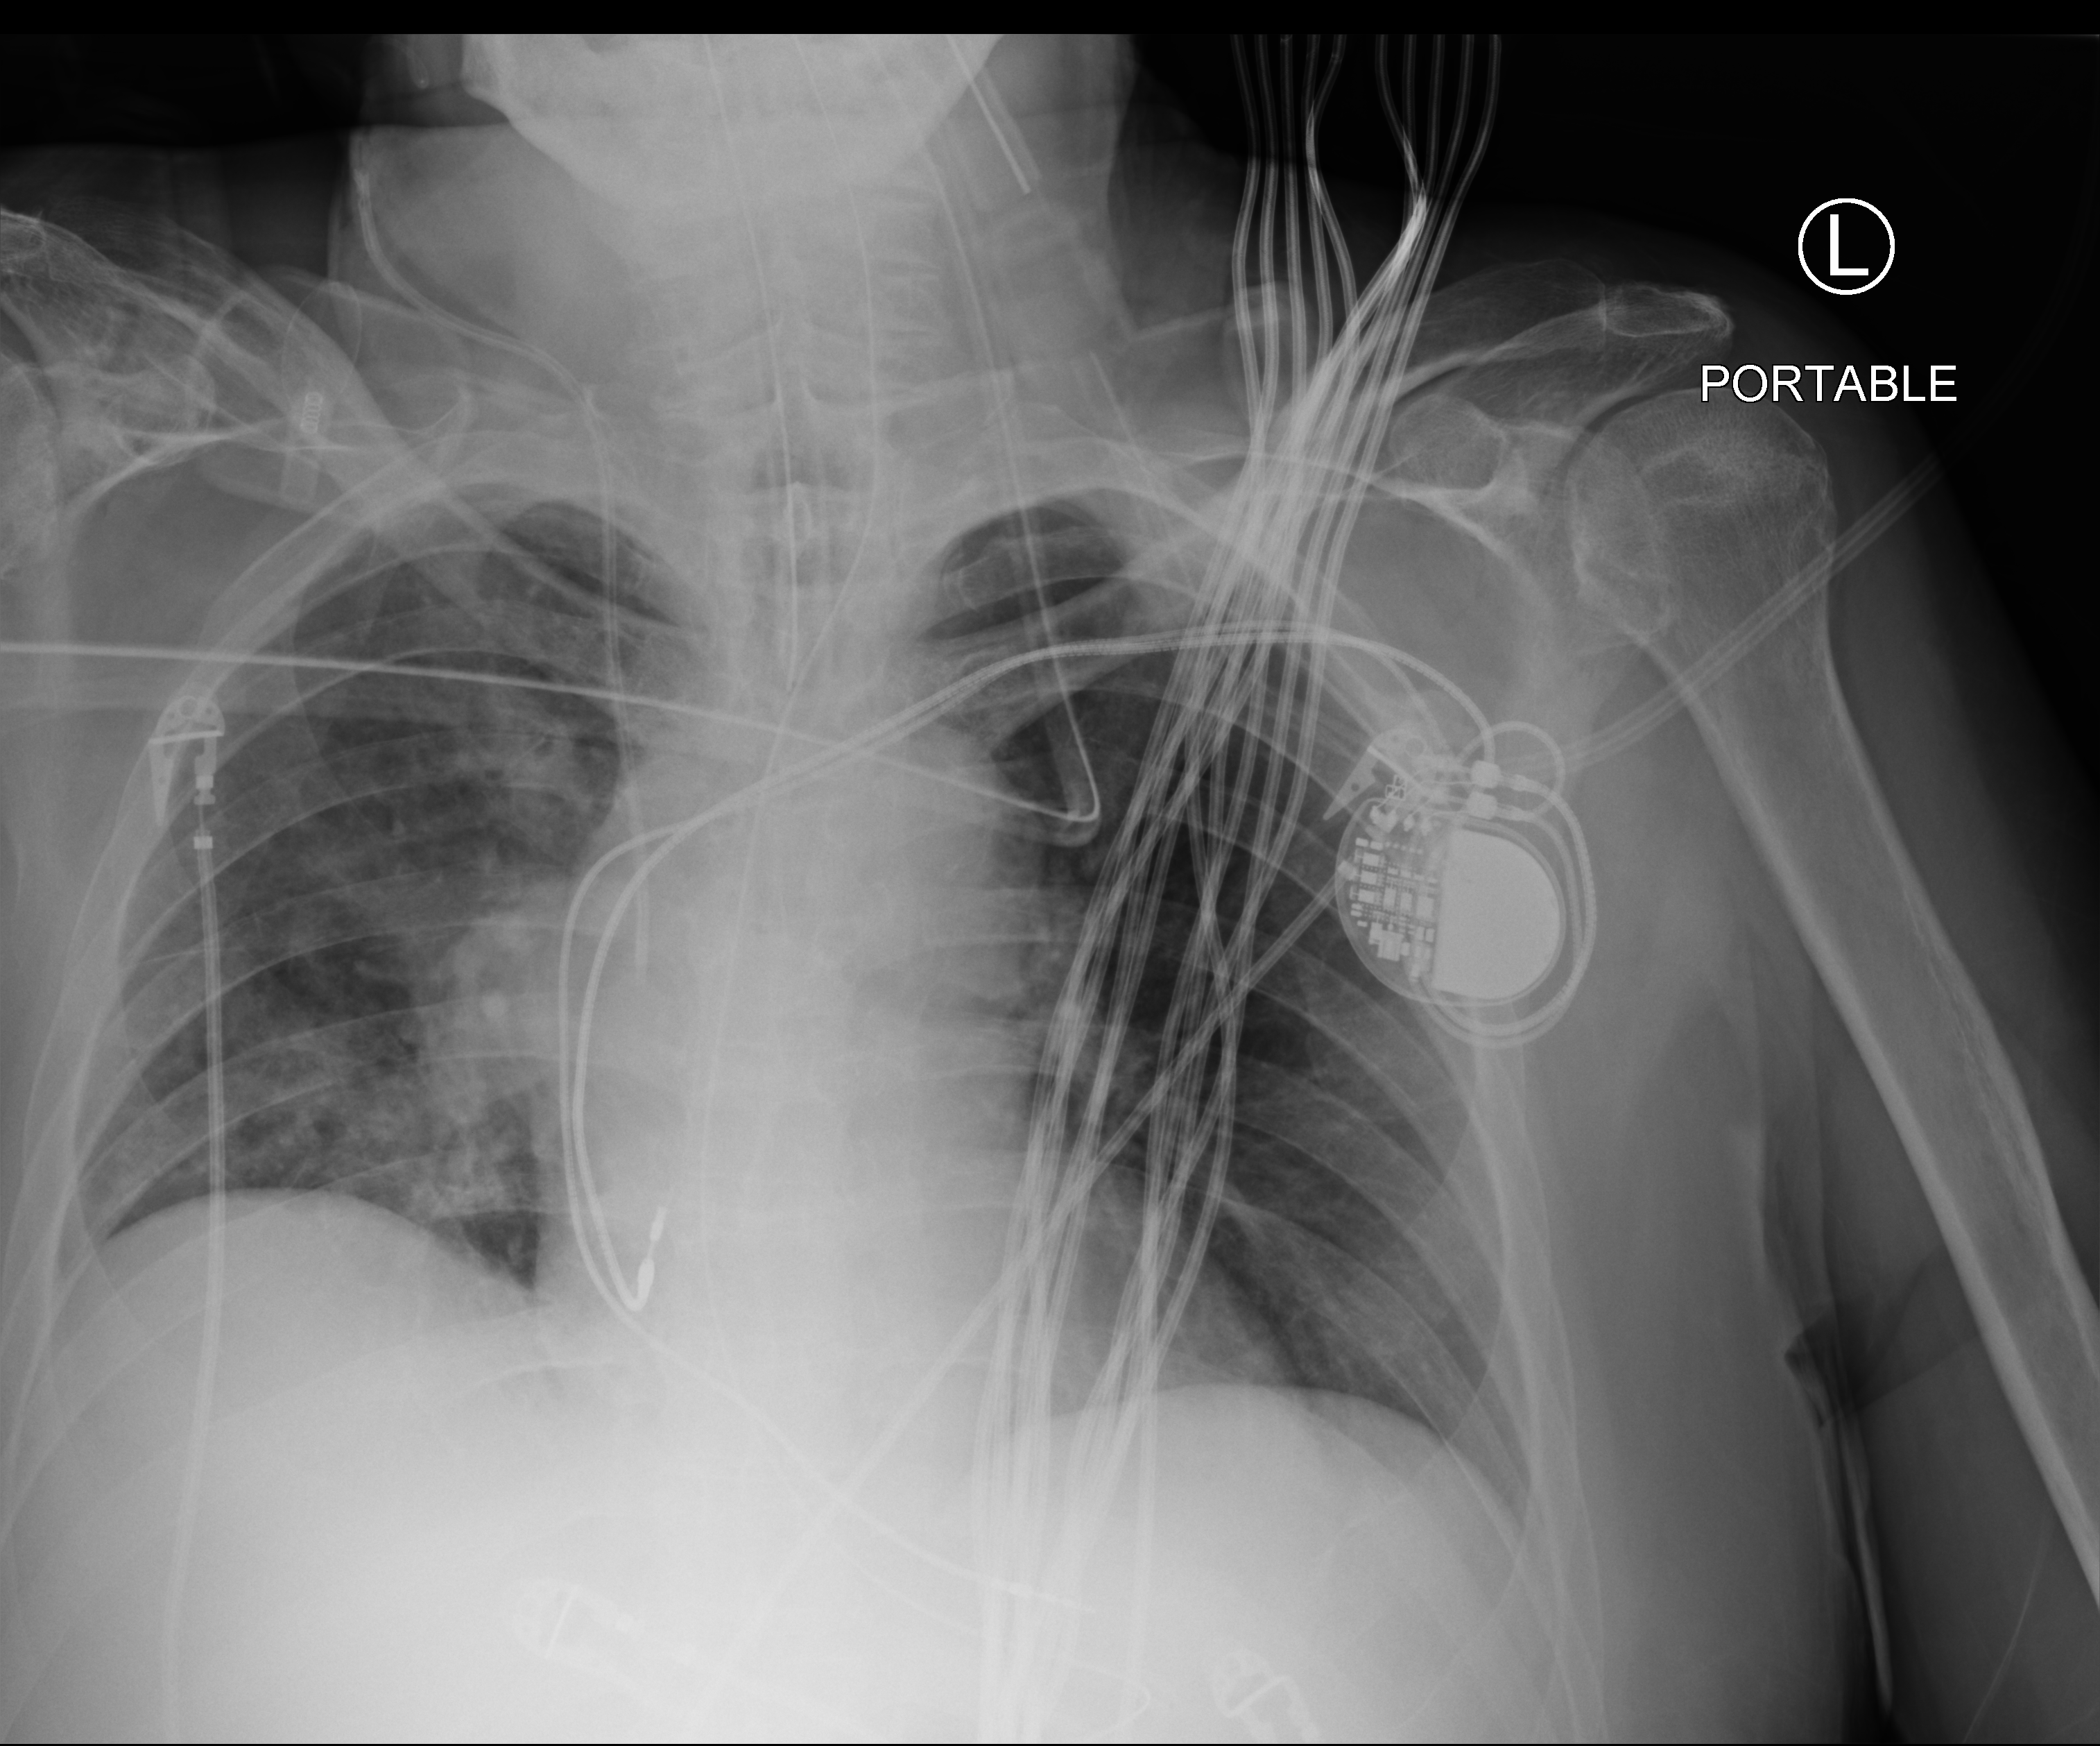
Chest X-ray, frontal view.
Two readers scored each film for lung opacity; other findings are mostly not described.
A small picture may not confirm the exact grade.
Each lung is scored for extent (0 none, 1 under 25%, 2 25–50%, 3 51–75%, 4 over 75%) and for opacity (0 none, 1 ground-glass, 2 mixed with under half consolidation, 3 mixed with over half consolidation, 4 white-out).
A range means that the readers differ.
Right lung extent 2–3, opacity 1–2; left lung extent 0, opacity 0. Mean totals: extent 2.5 of 8, opacity 1.5 of 8.